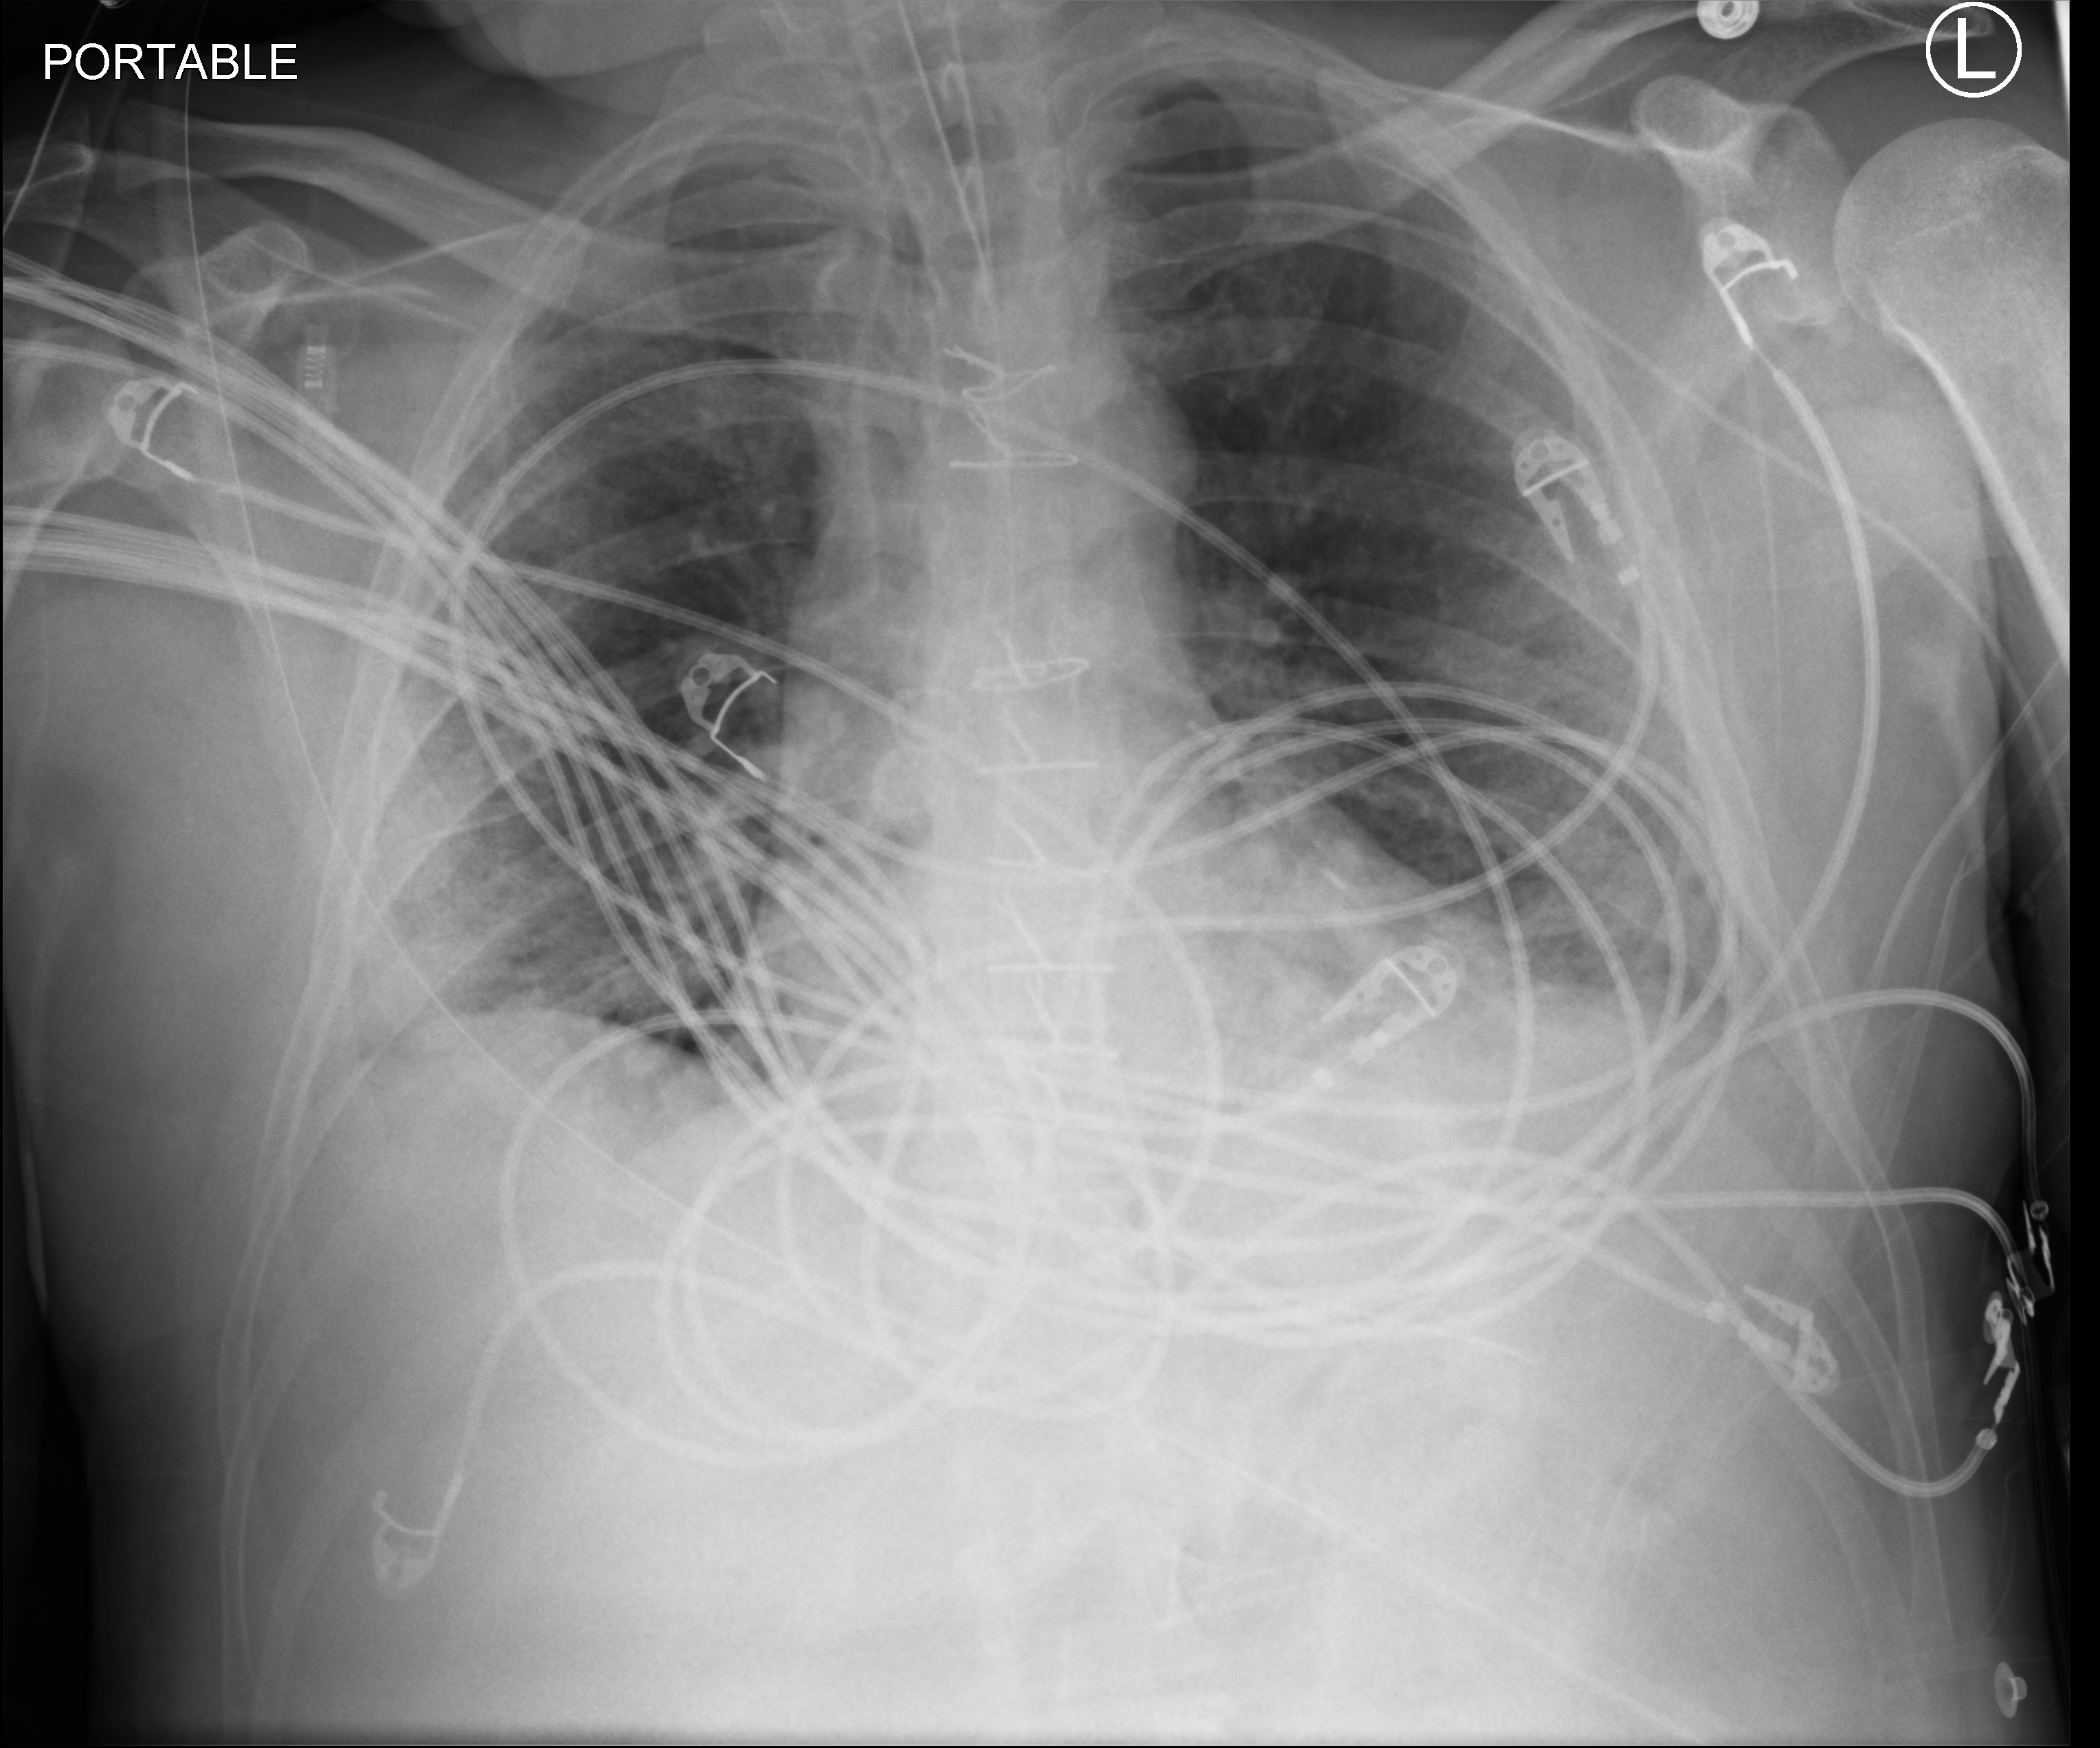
Frontal chest radiograph.
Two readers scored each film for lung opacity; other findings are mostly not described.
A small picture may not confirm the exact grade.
Right lung: ground-glass opacity, involving 25–75% (readers differ). Left lung: ground-glass opacity, involving 25–50%.